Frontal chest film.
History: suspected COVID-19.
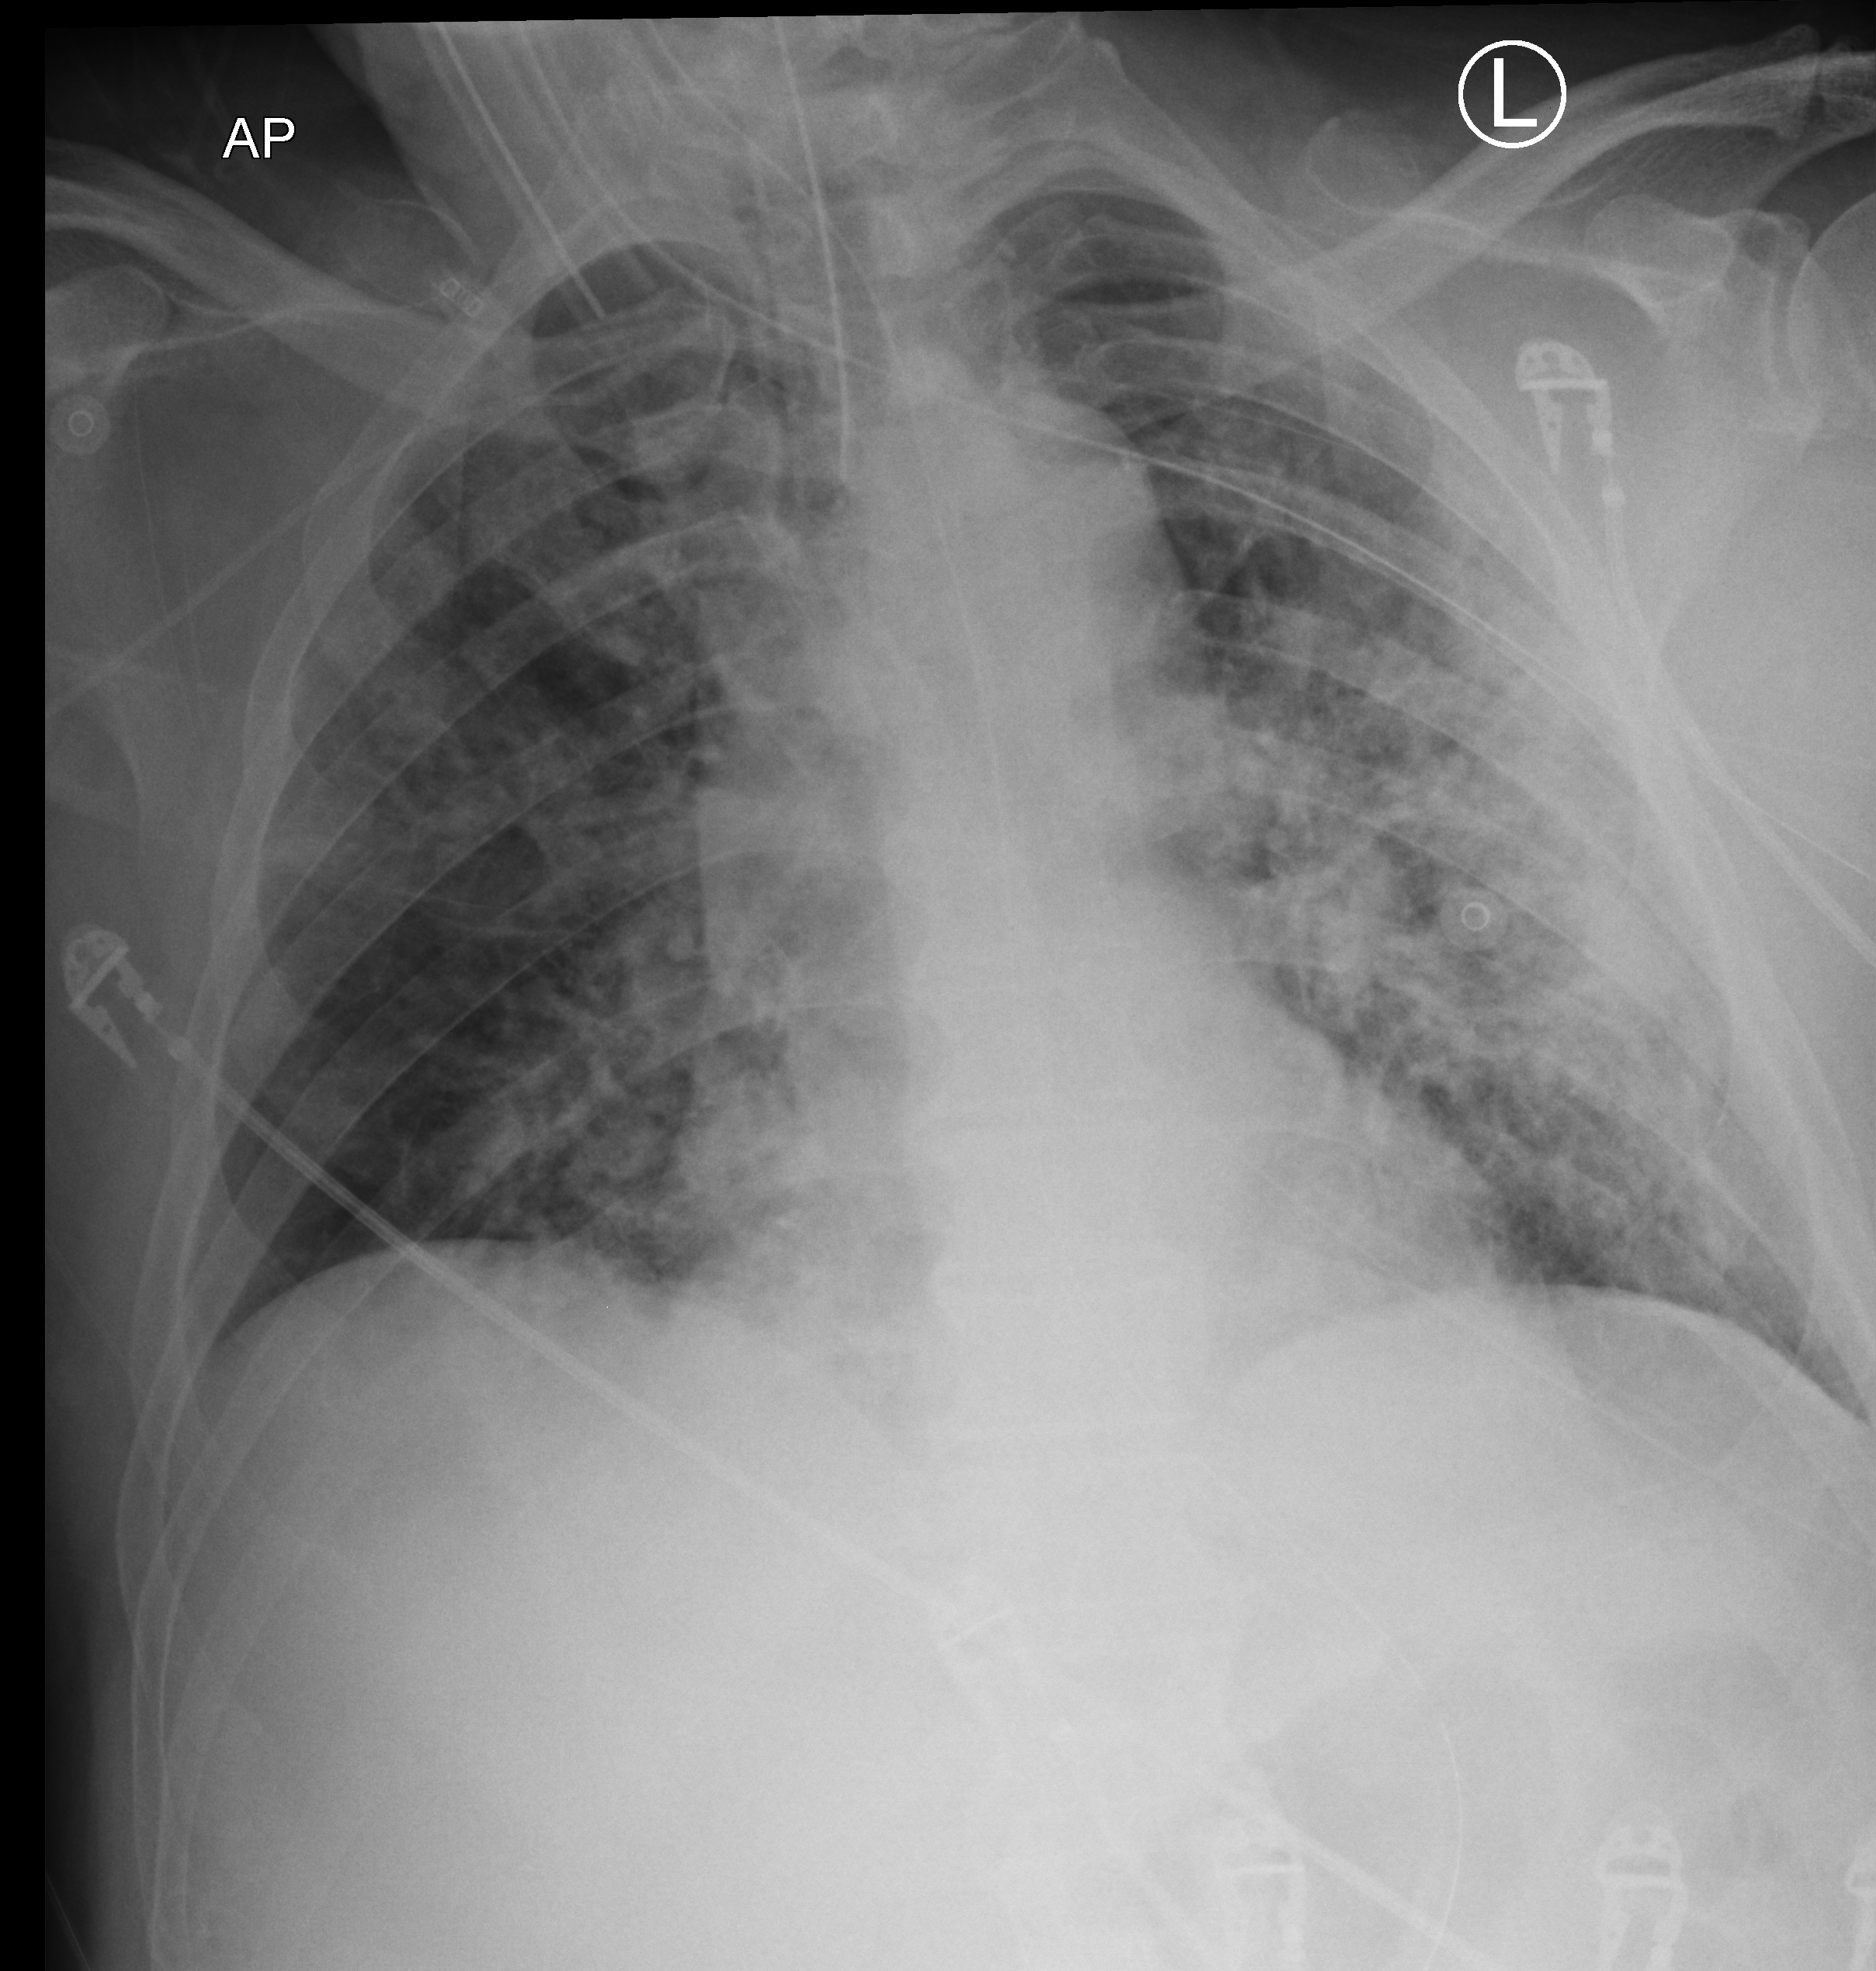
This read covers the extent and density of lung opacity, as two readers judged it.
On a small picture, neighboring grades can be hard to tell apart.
Right lung: one reader saw mixed opacity, mostly ground-glass, involving 51–75%; the other saw mixed opacity, mostly consolidation, involving 51–75%. Left lung: mixed opacity, mostly consolidation, involving 51–100% (readers differ).